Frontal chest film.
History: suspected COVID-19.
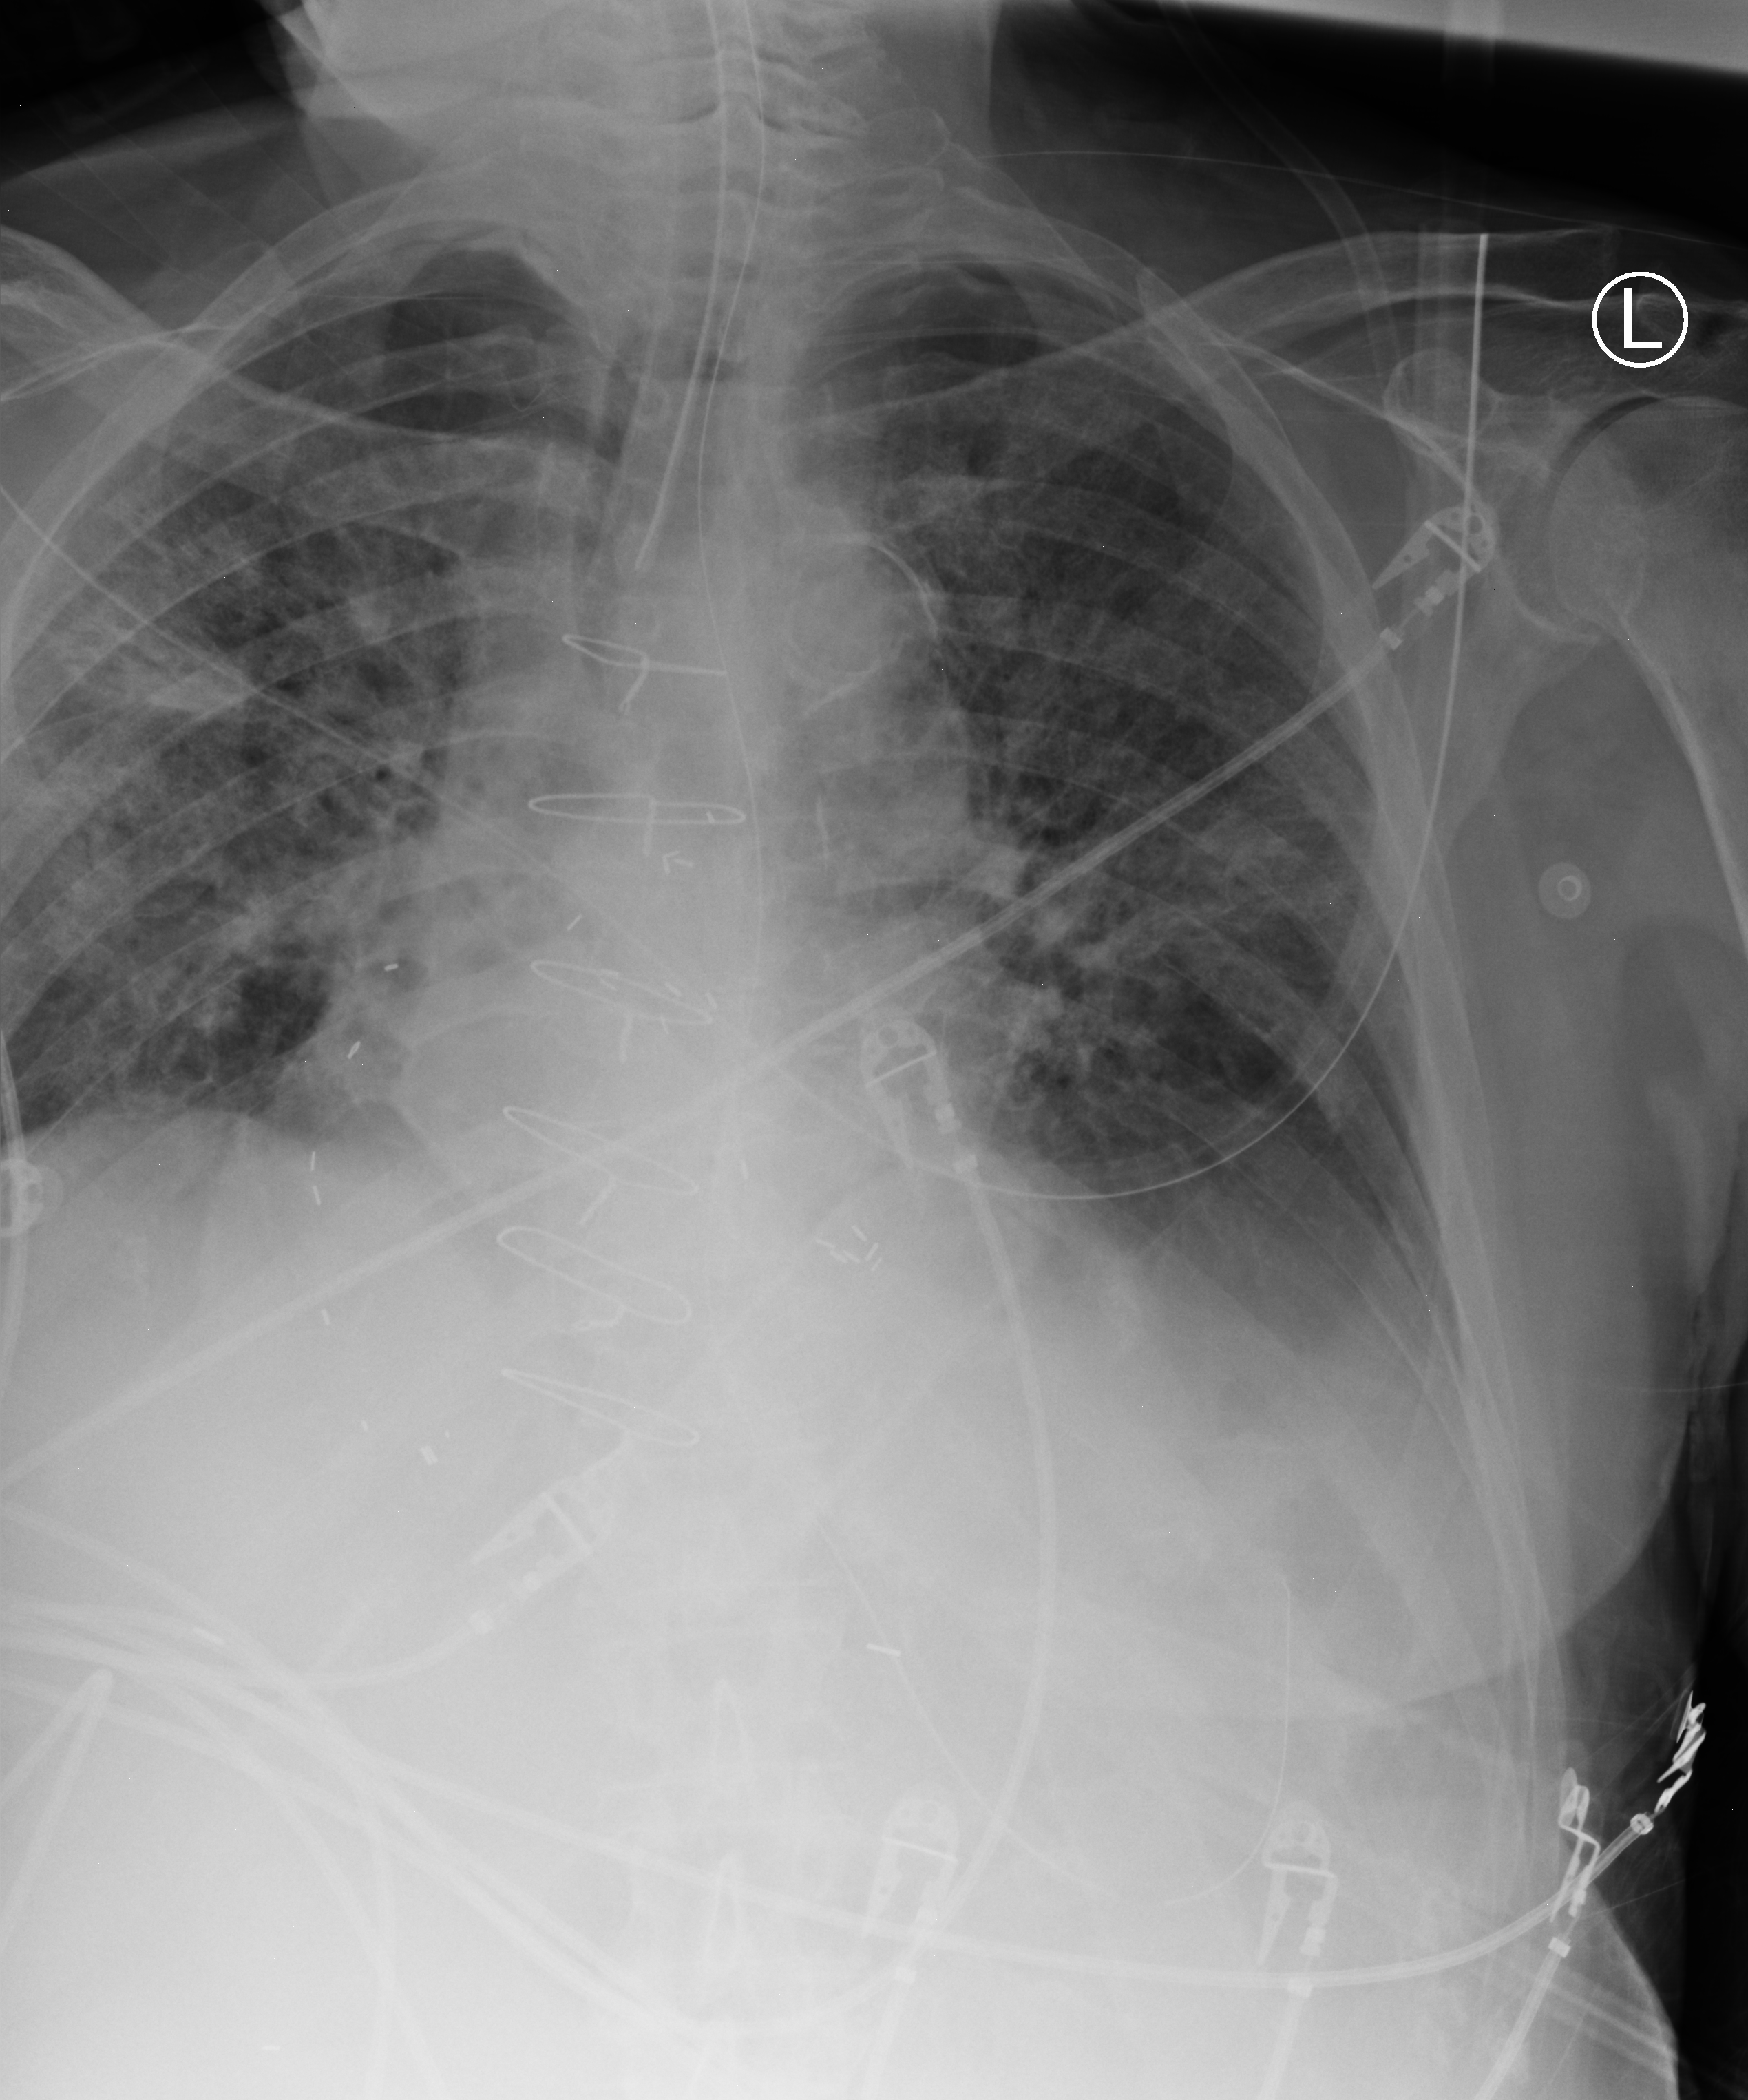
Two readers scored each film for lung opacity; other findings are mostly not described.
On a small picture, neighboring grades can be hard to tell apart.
Right lung: one reader saw mixed opacity, mostly ground-glass, involving 51–75%; the other saw mixed opacity, mostly consolidation, involving 51–75%. Left lung: one reader saw ground-glass opacity, involving 25–50%; the other saw mixed opacity, mostly ground-glass, involving 51–75%.